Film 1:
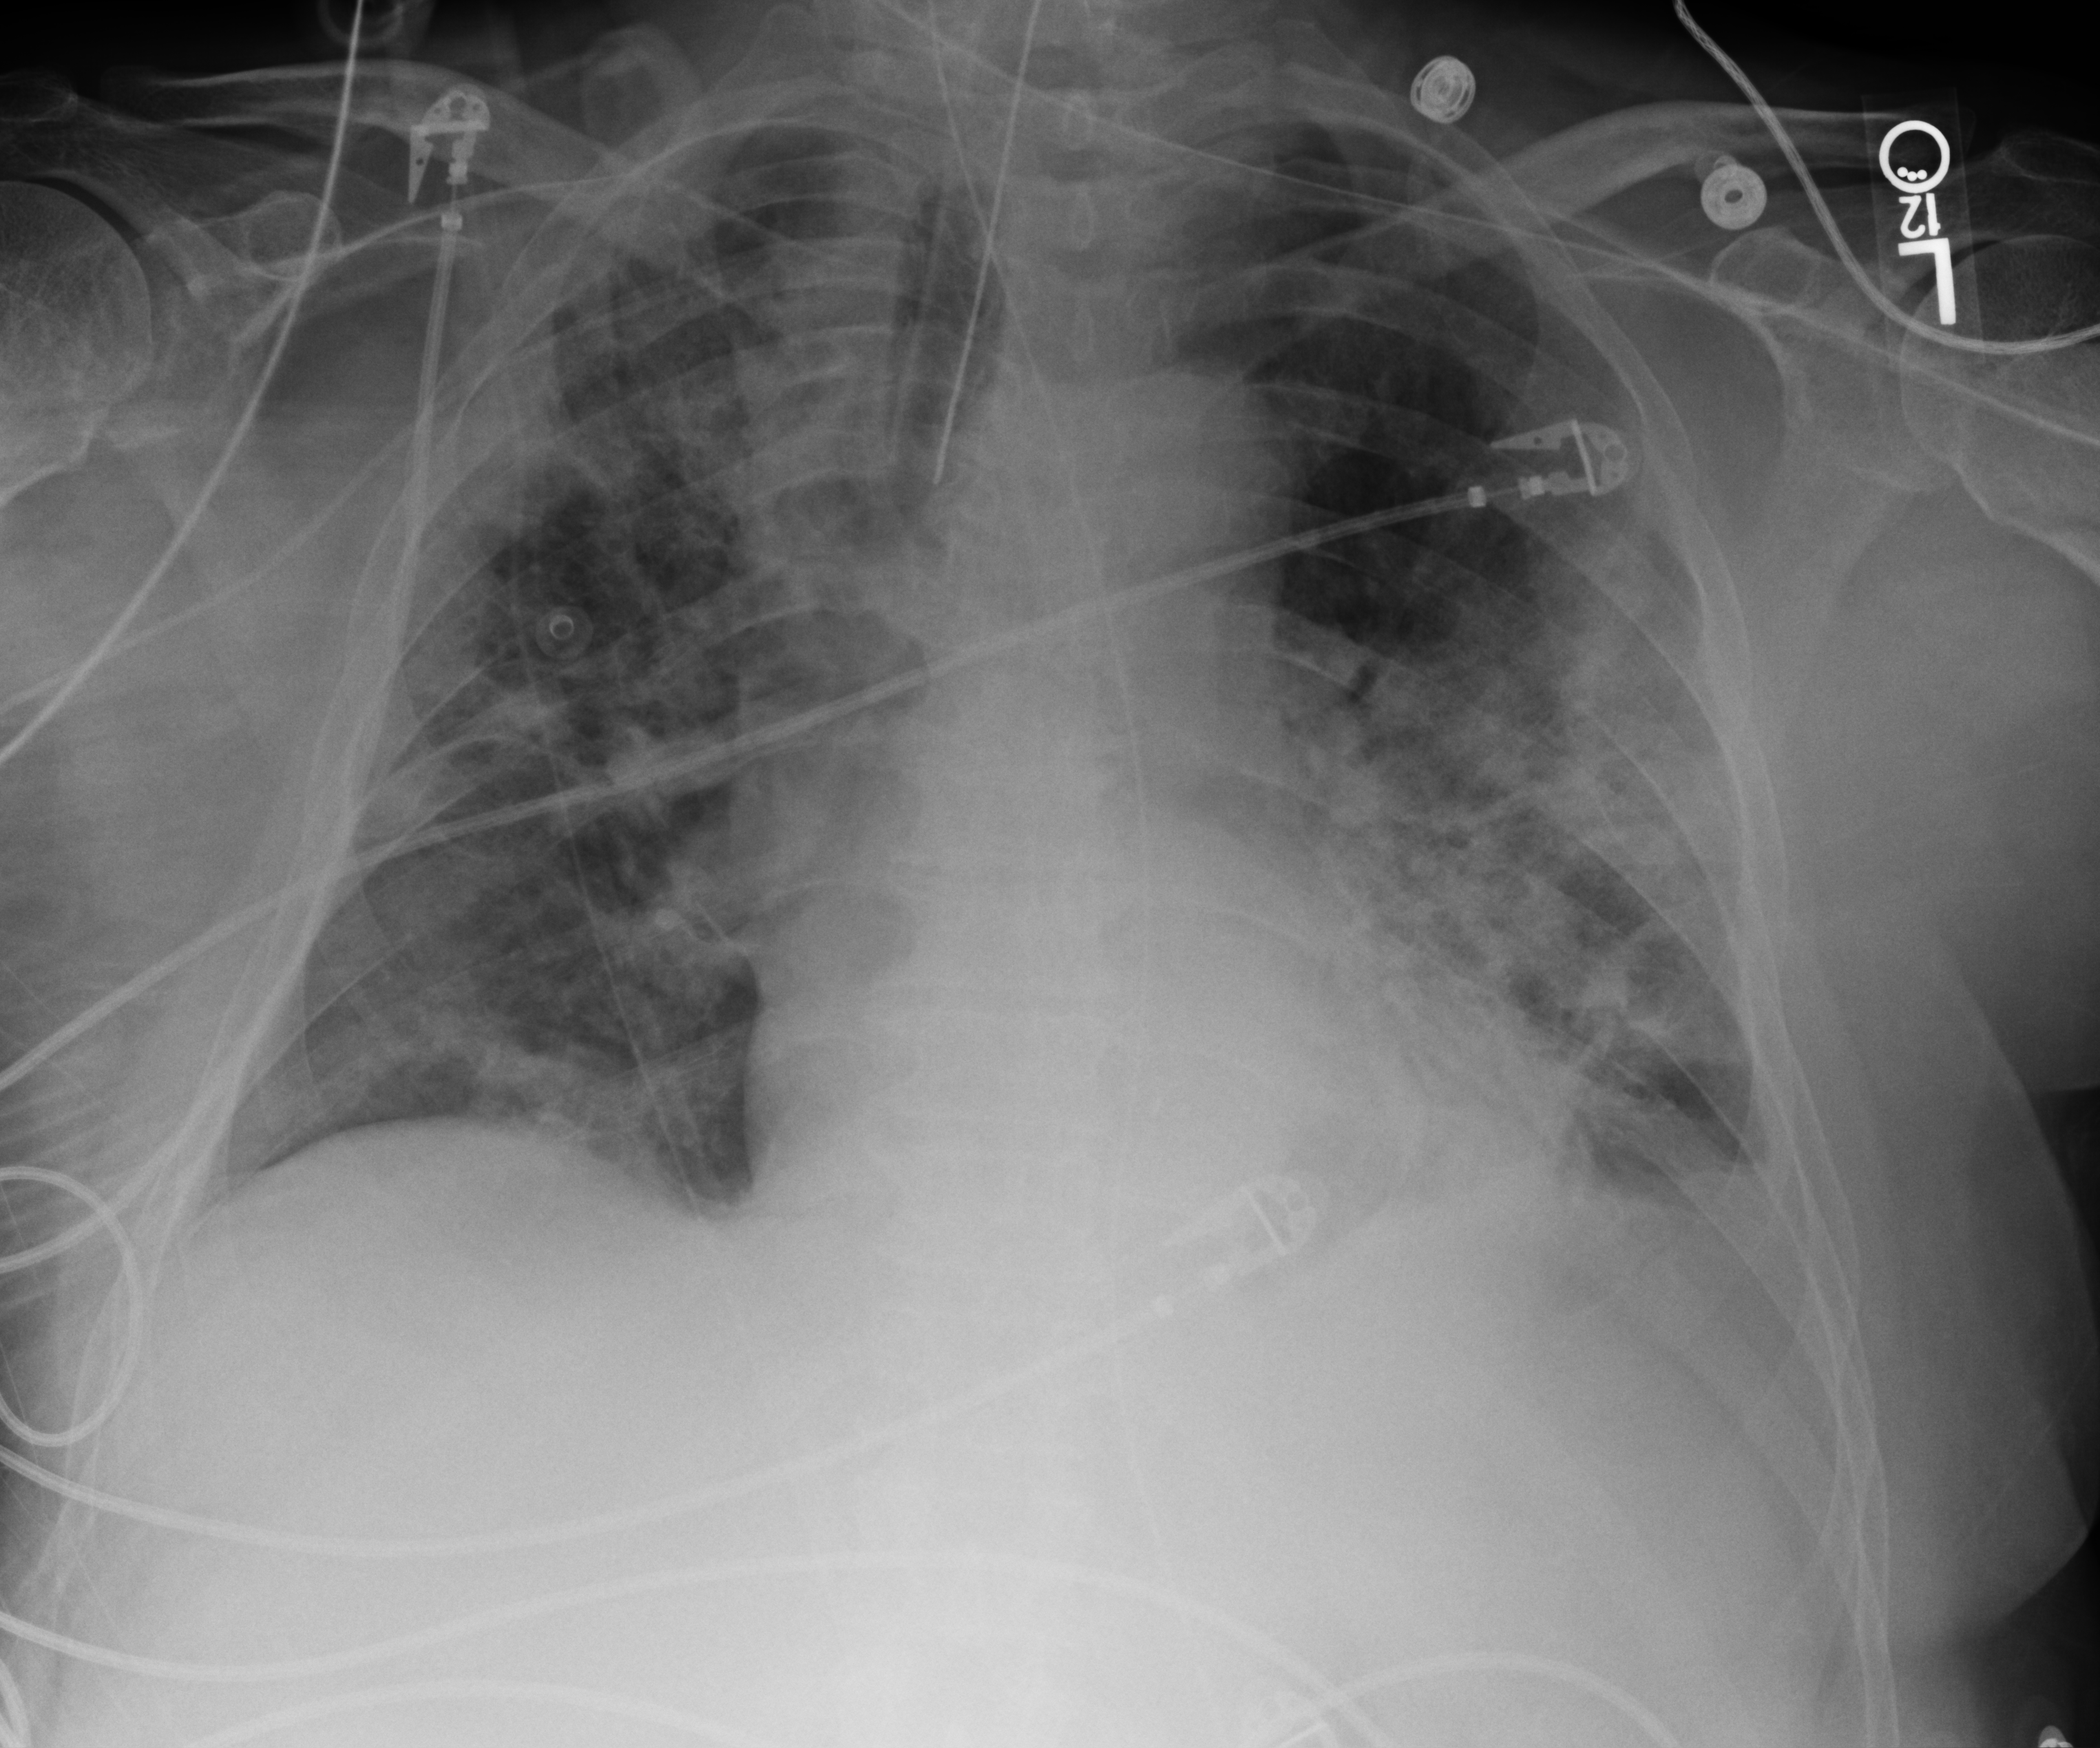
Chest X-ray, frontal view.
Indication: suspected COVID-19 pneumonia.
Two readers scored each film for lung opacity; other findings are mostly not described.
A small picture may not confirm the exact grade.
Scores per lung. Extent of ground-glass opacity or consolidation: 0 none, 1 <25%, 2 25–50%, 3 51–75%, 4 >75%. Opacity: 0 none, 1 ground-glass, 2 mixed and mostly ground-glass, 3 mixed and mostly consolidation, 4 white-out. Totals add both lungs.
Reader 1: extent right 4, left 3 (total 7); opacity right 2, left 3 (total 5).
Reader 2: extent right 4, left 3 (total 7); opacity right 3, left 3 (total 6).
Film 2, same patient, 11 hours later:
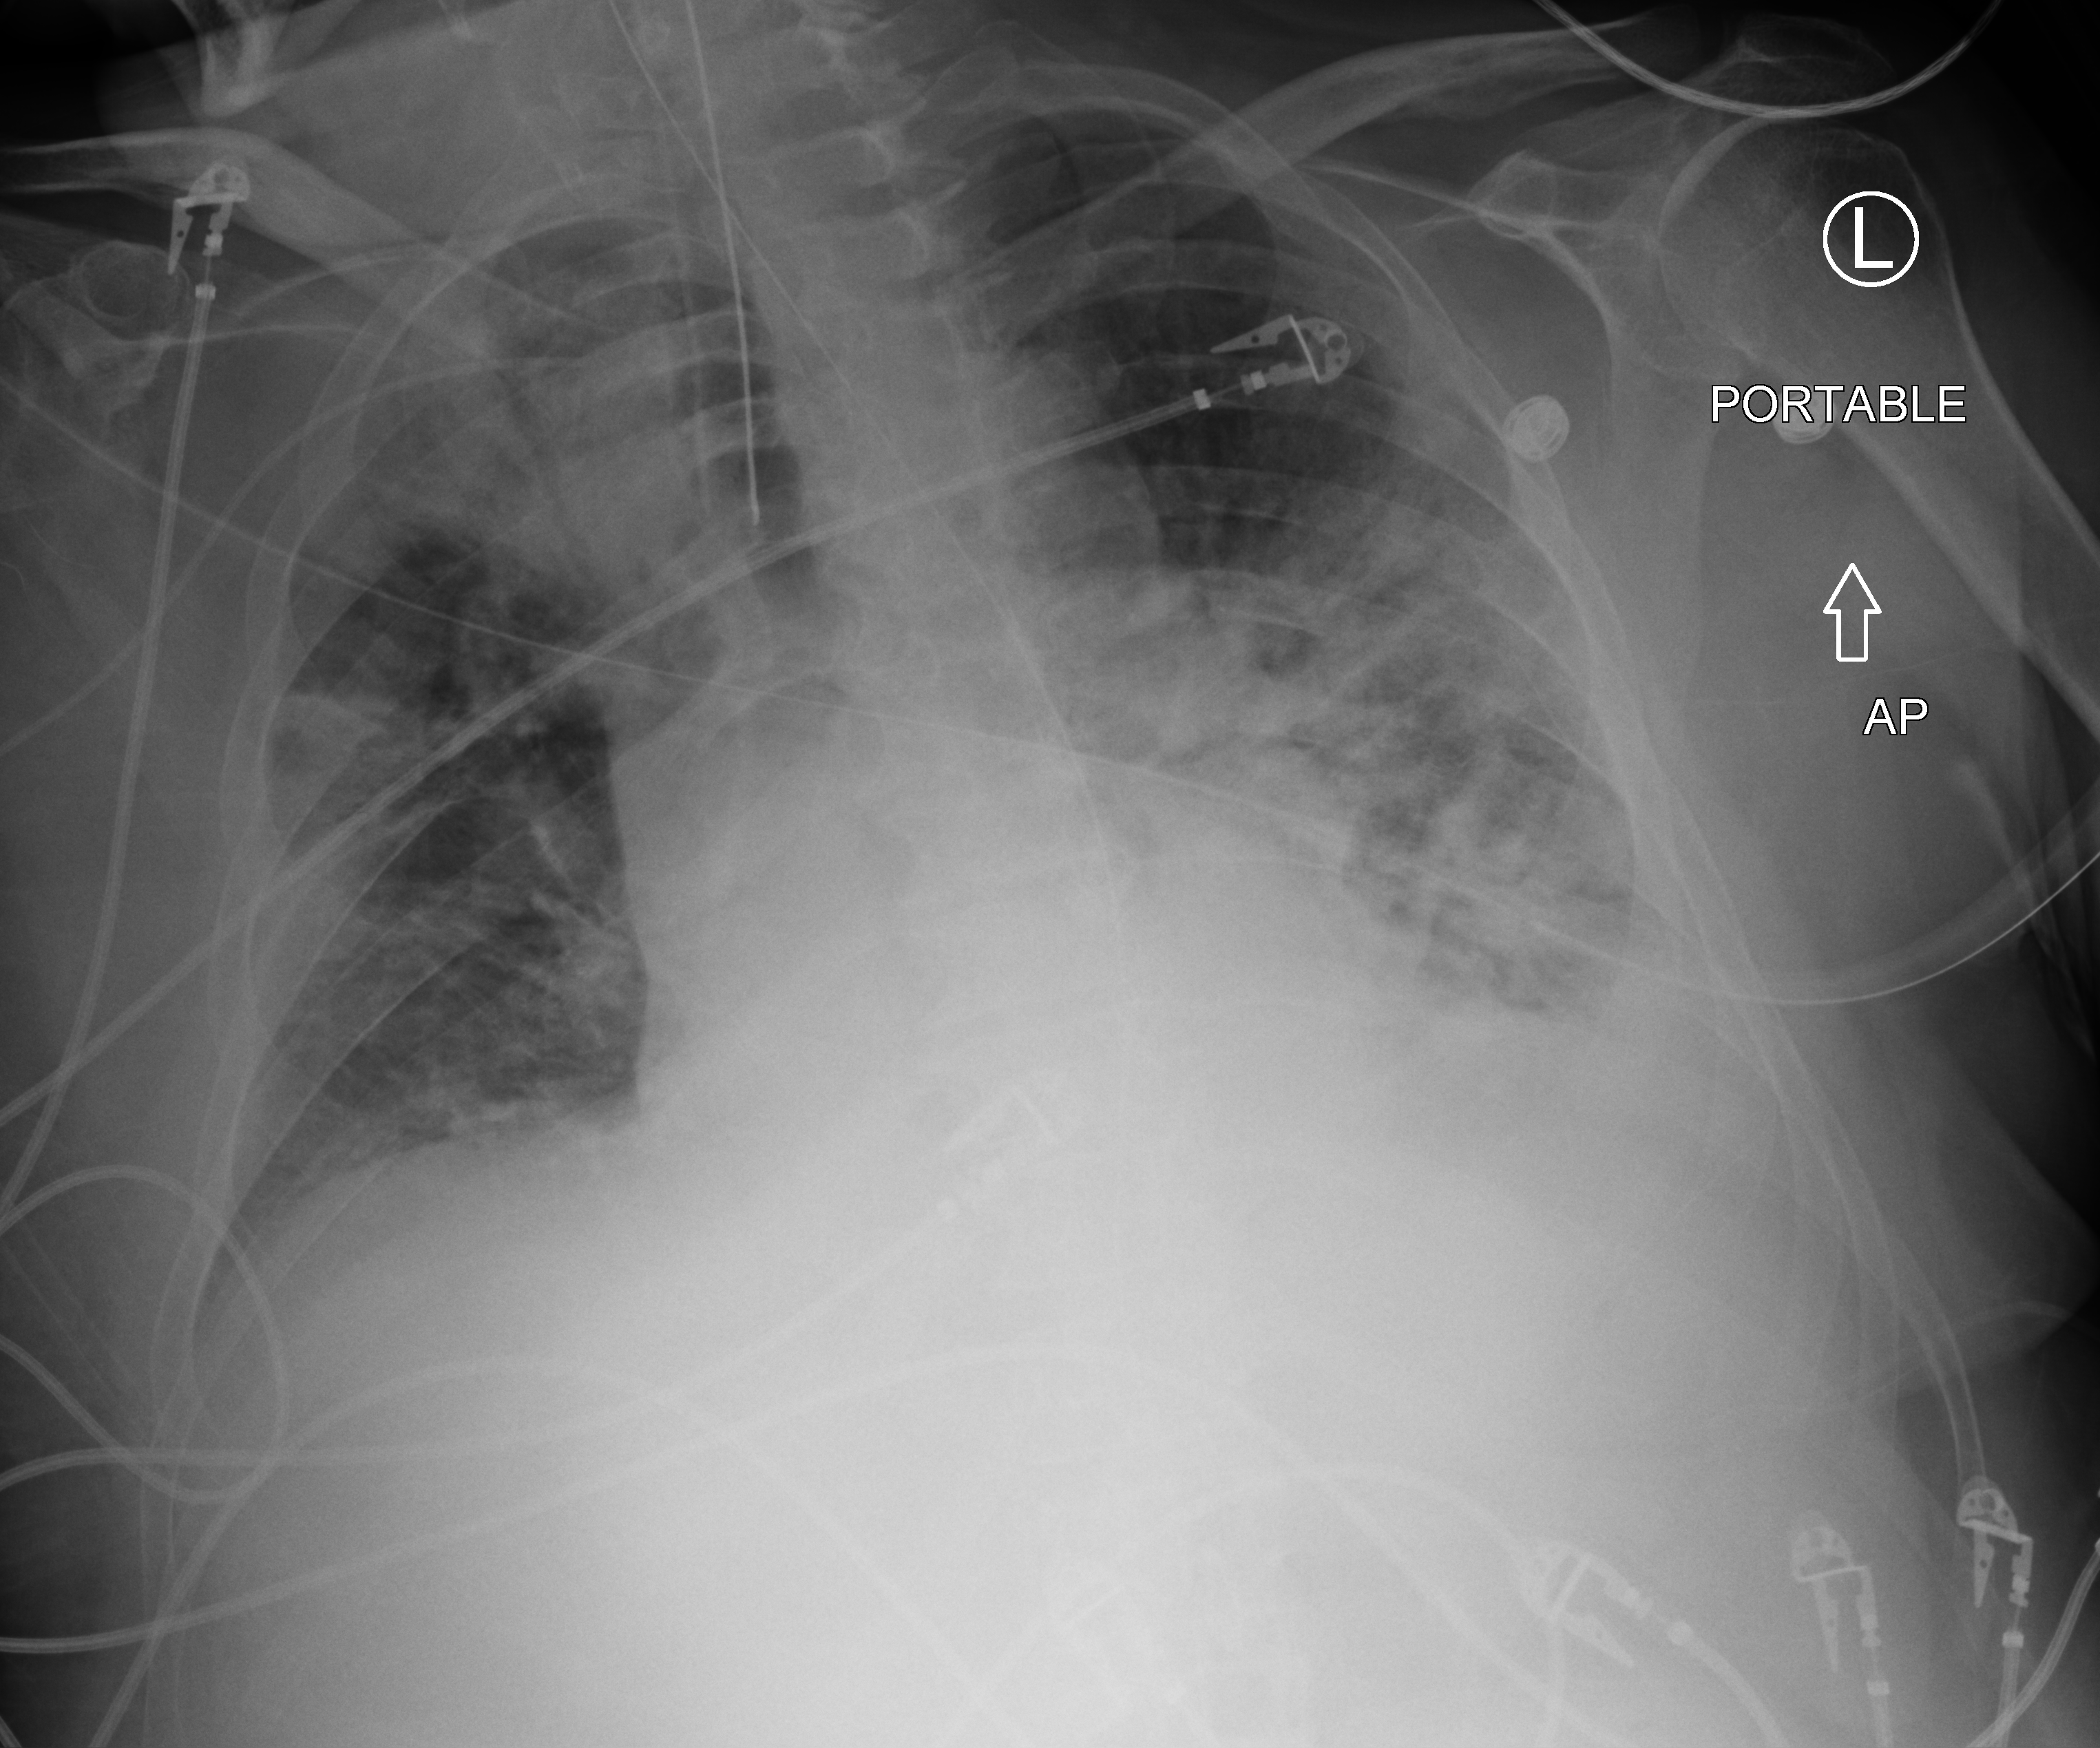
Reader 1: extent right 4, left 3 (total 7); opacity right 3, left 3 (total 6).
Reader 2: extent right 4, left 3 (total 7); opacity right 3, left 3 (total 6).
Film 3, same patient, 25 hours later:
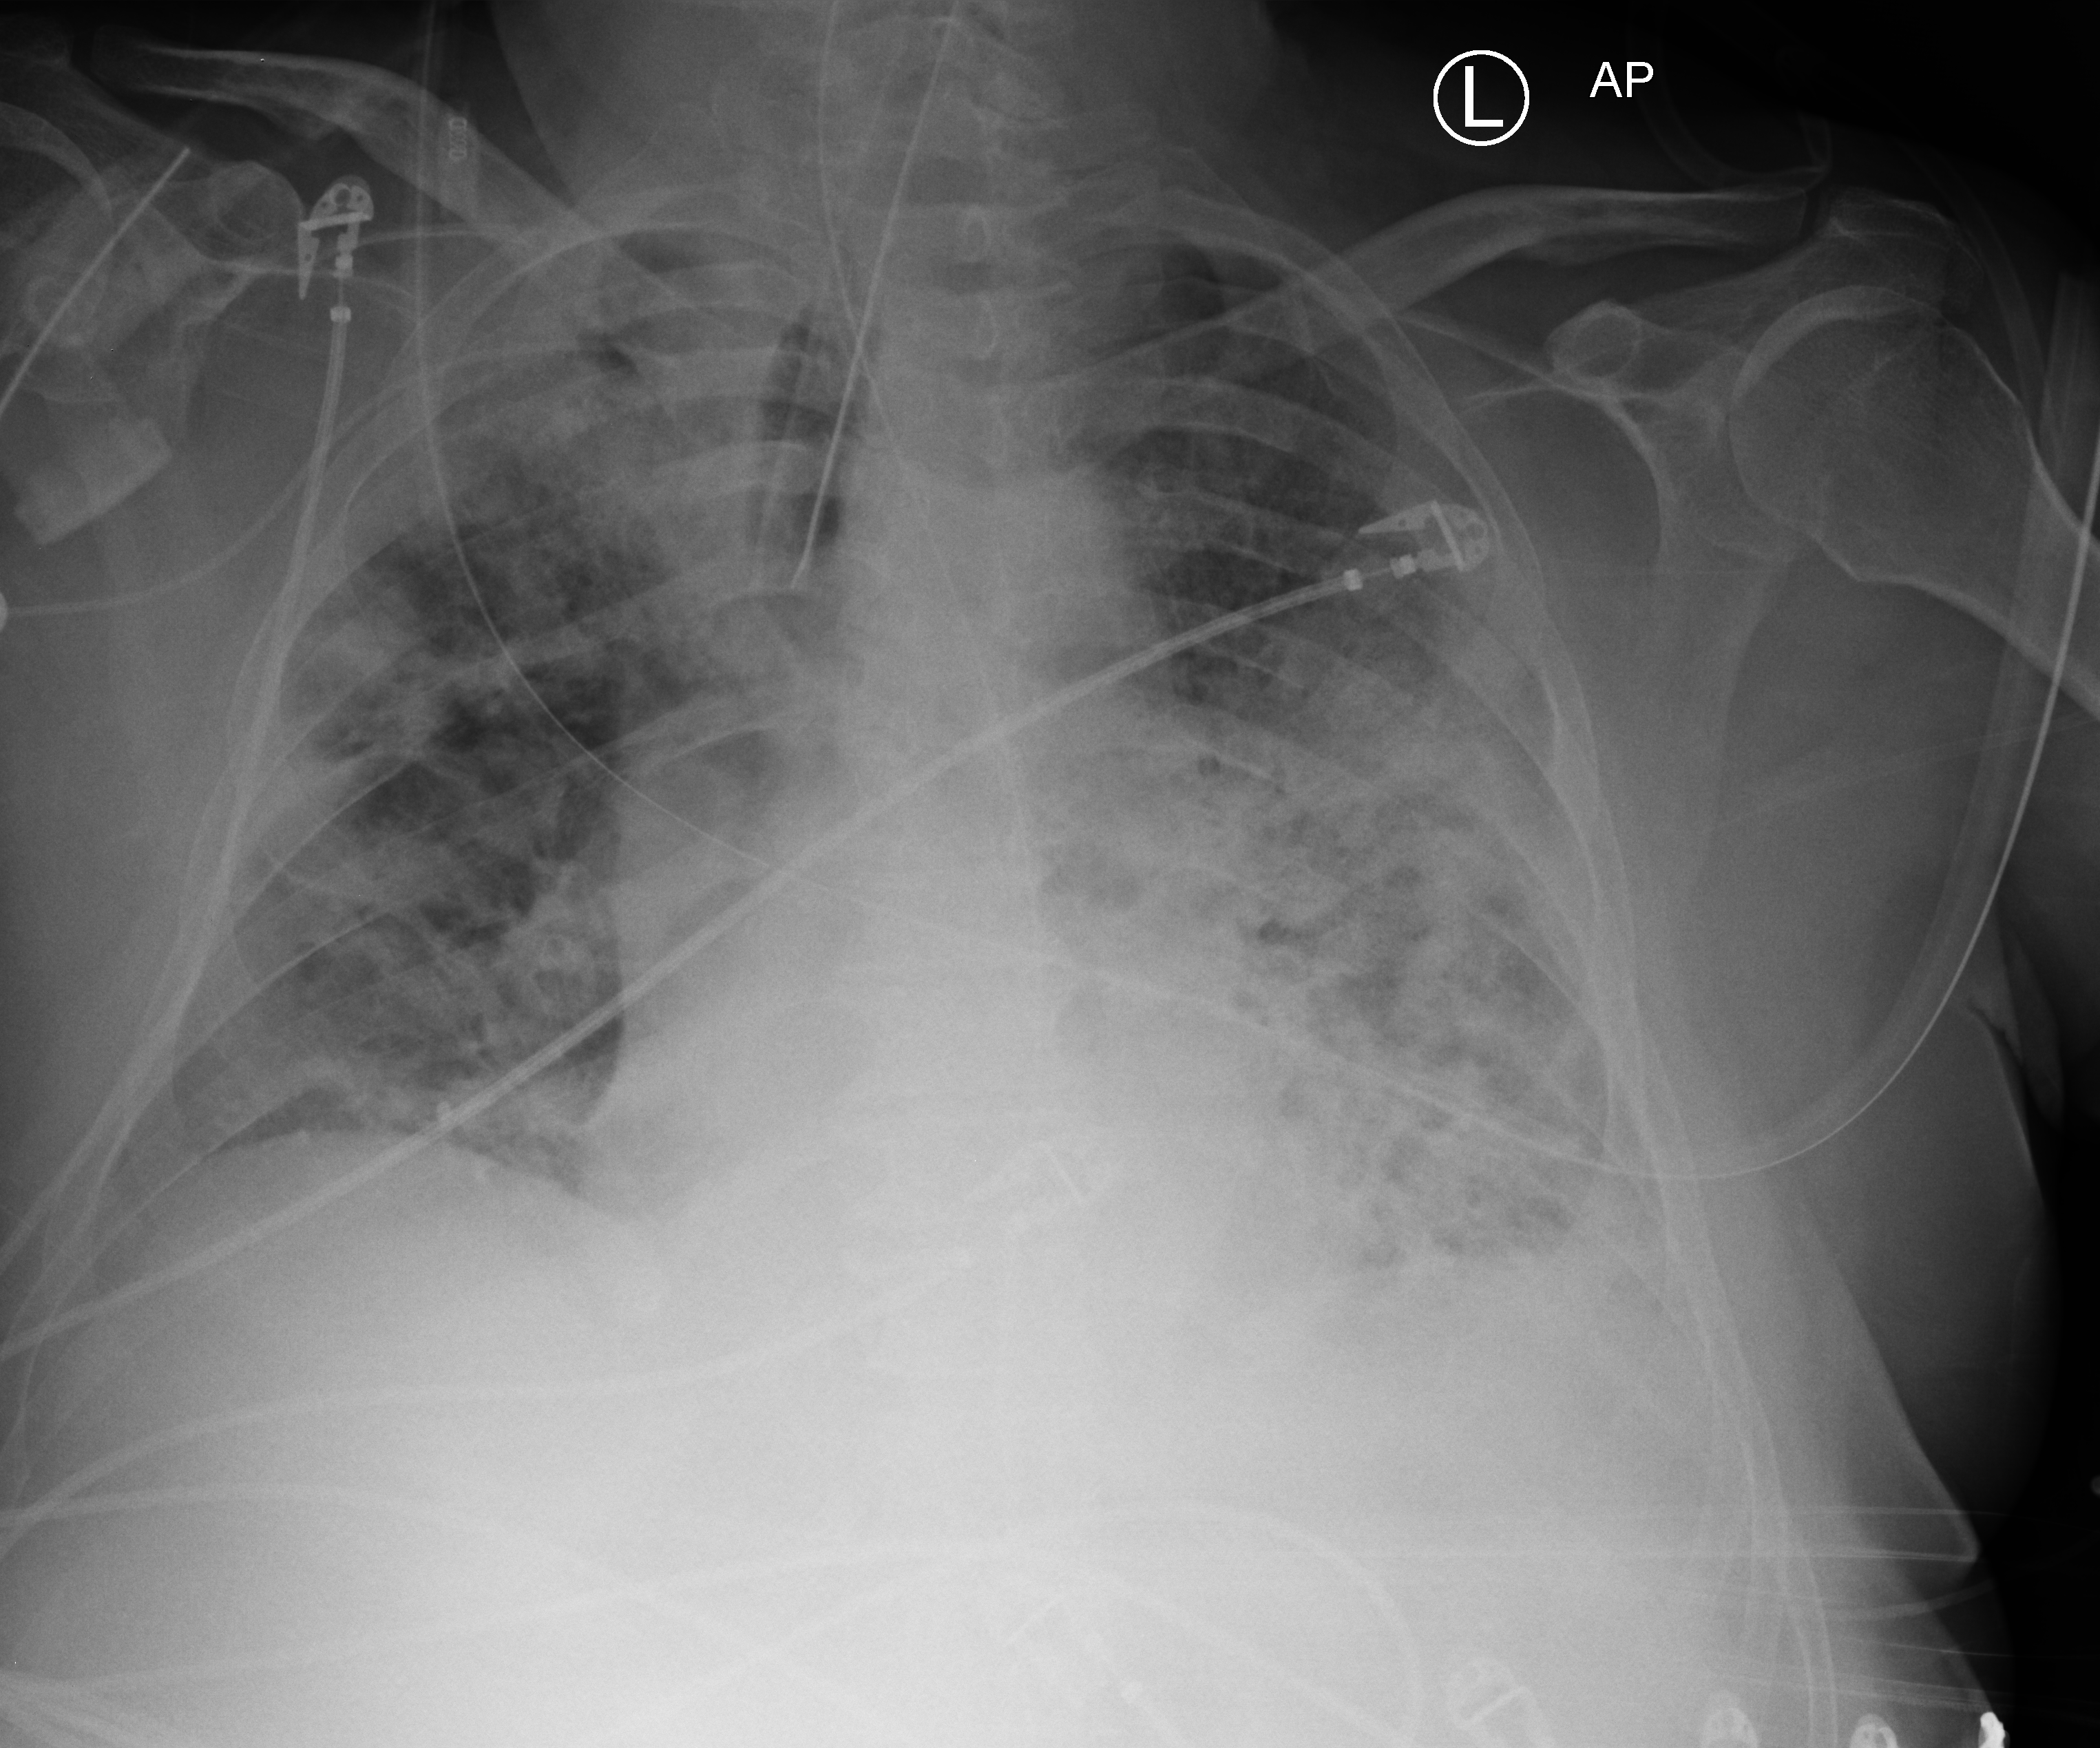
Reader 1: extent right 4, left 4 (total 8); opacity right 3, left 3 (total 6).
Reader 2: extent right 4, left 3 (total 7); opacity right 3, left 3 (total 6).
From the first film to the last, mean total extent rose from 7 to 7.5 of 8.